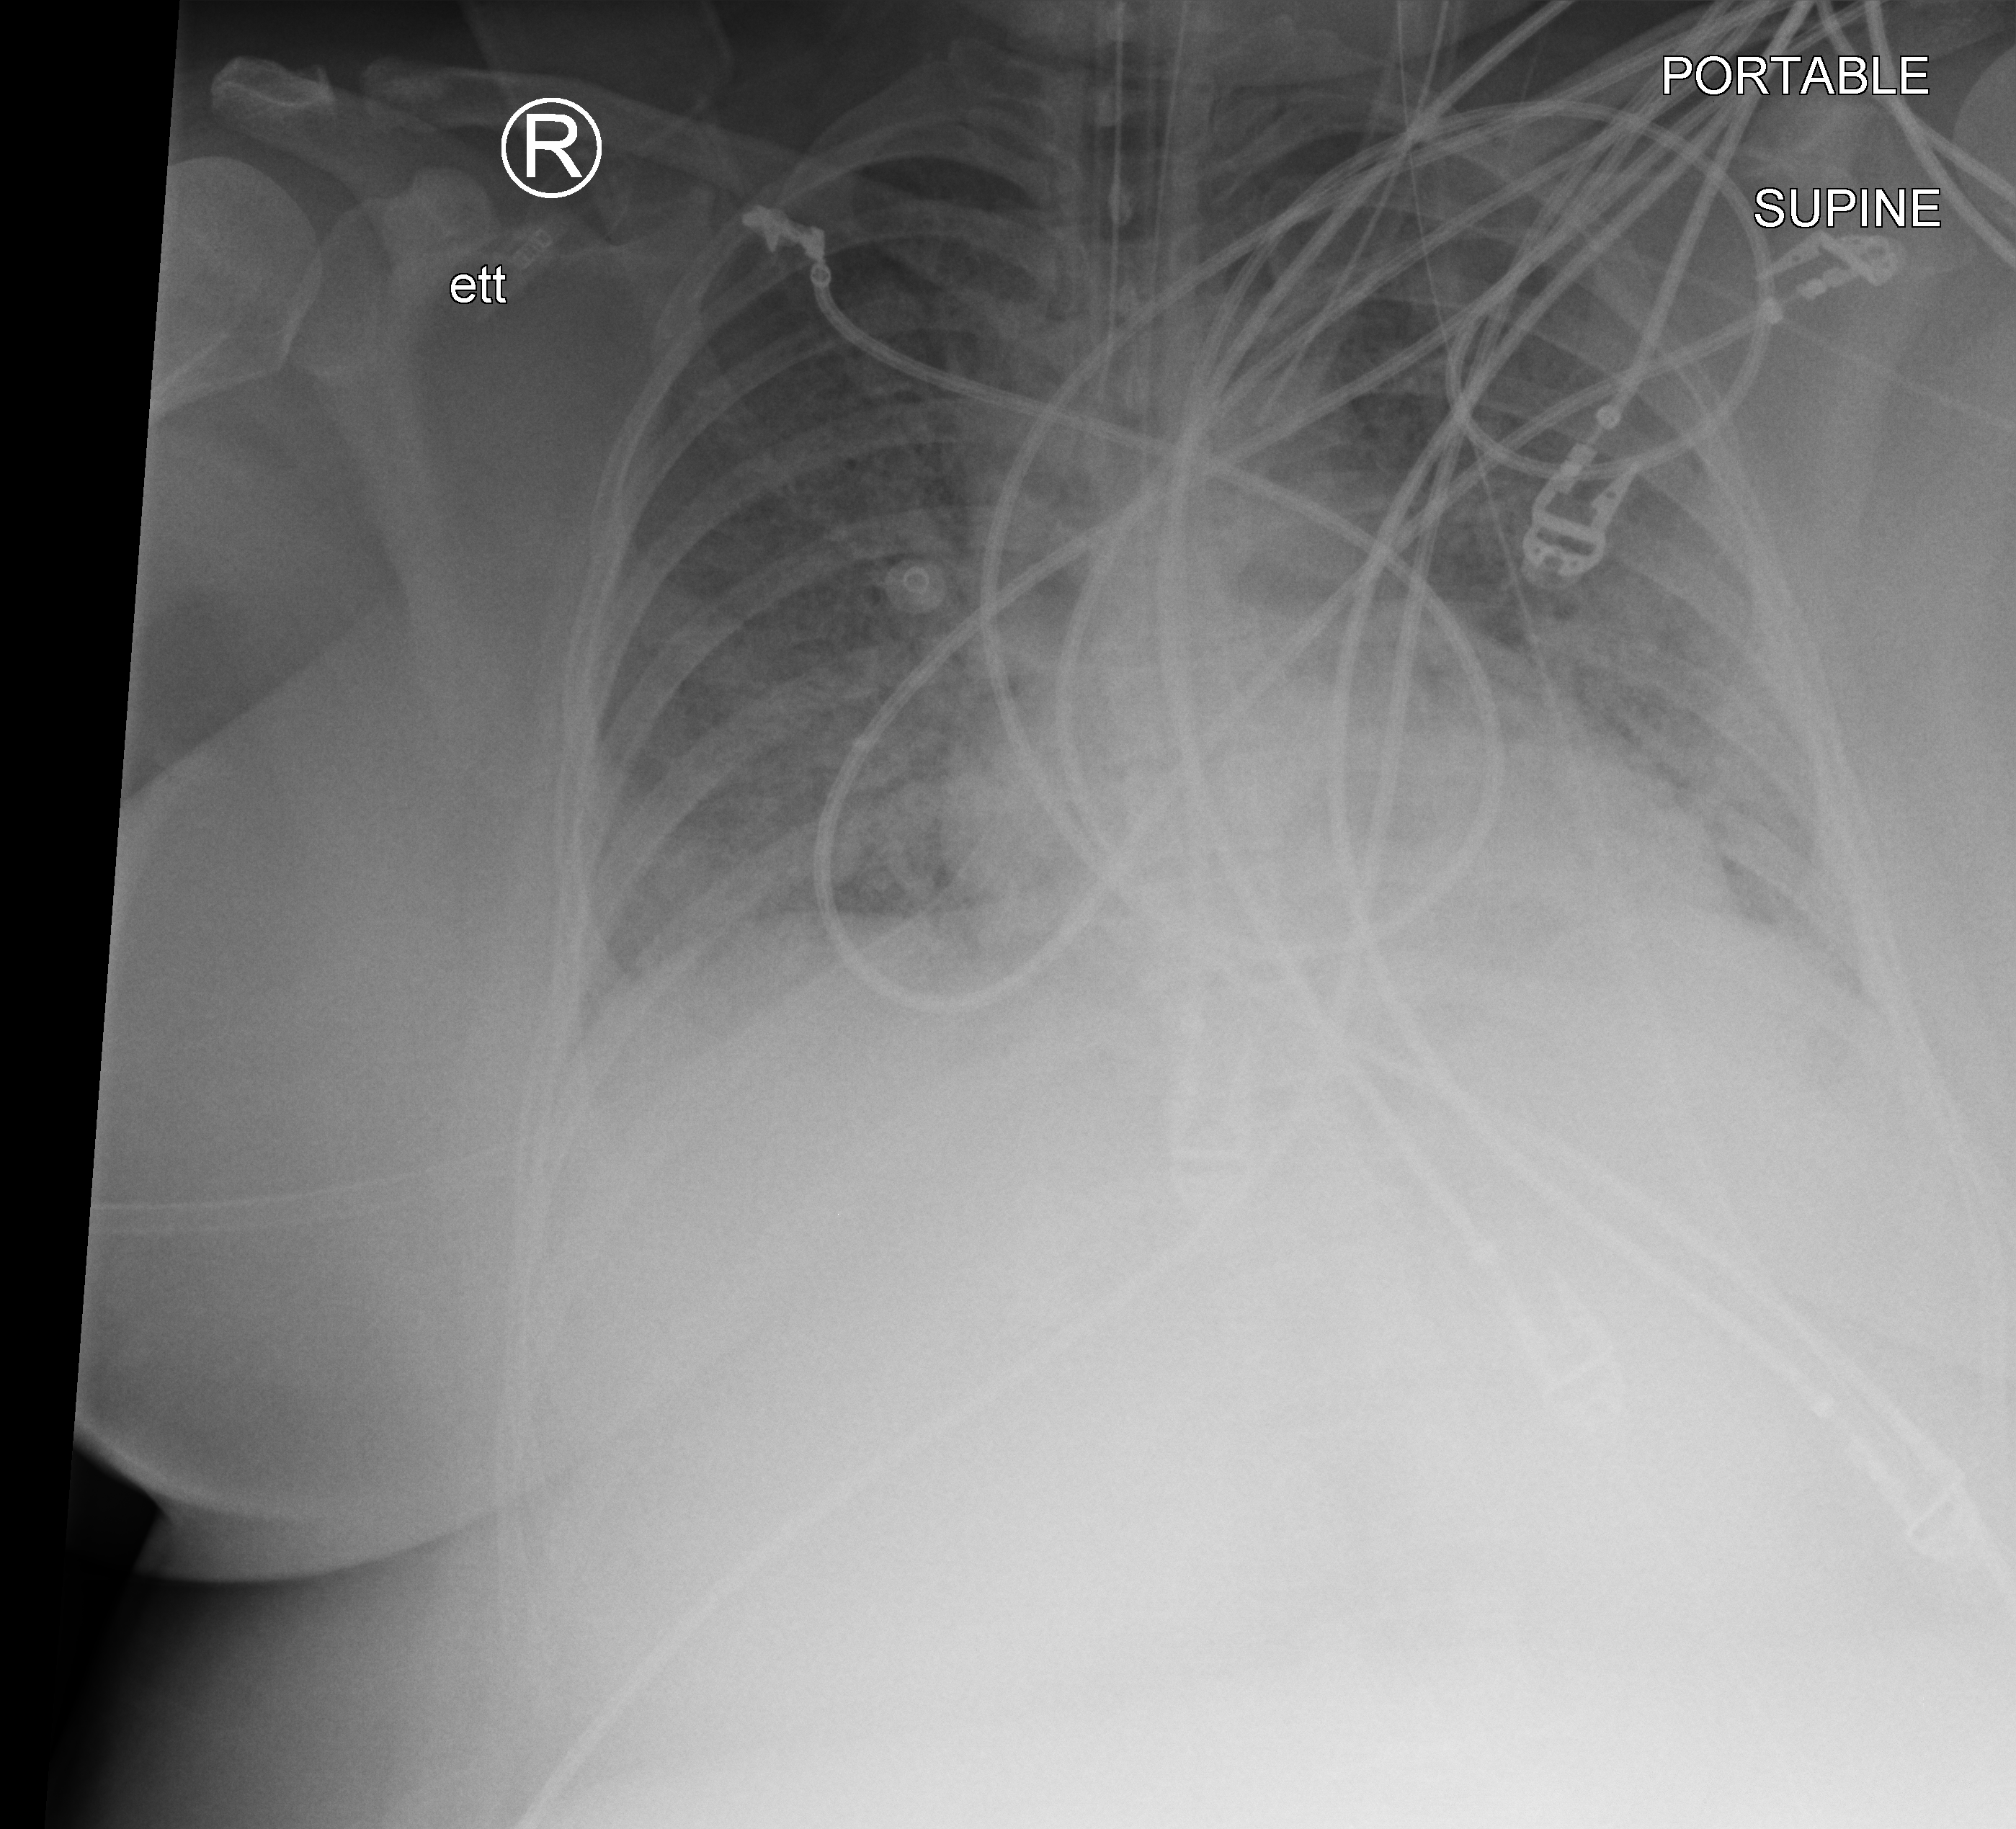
Frontal chest radiograph.
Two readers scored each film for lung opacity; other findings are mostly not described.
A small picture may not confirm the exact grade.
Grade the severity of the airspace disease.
Right lung: ground-glass opacity, involving 51–100% (readers differ). Left lung: ground-glass opacity, involving over 75%.